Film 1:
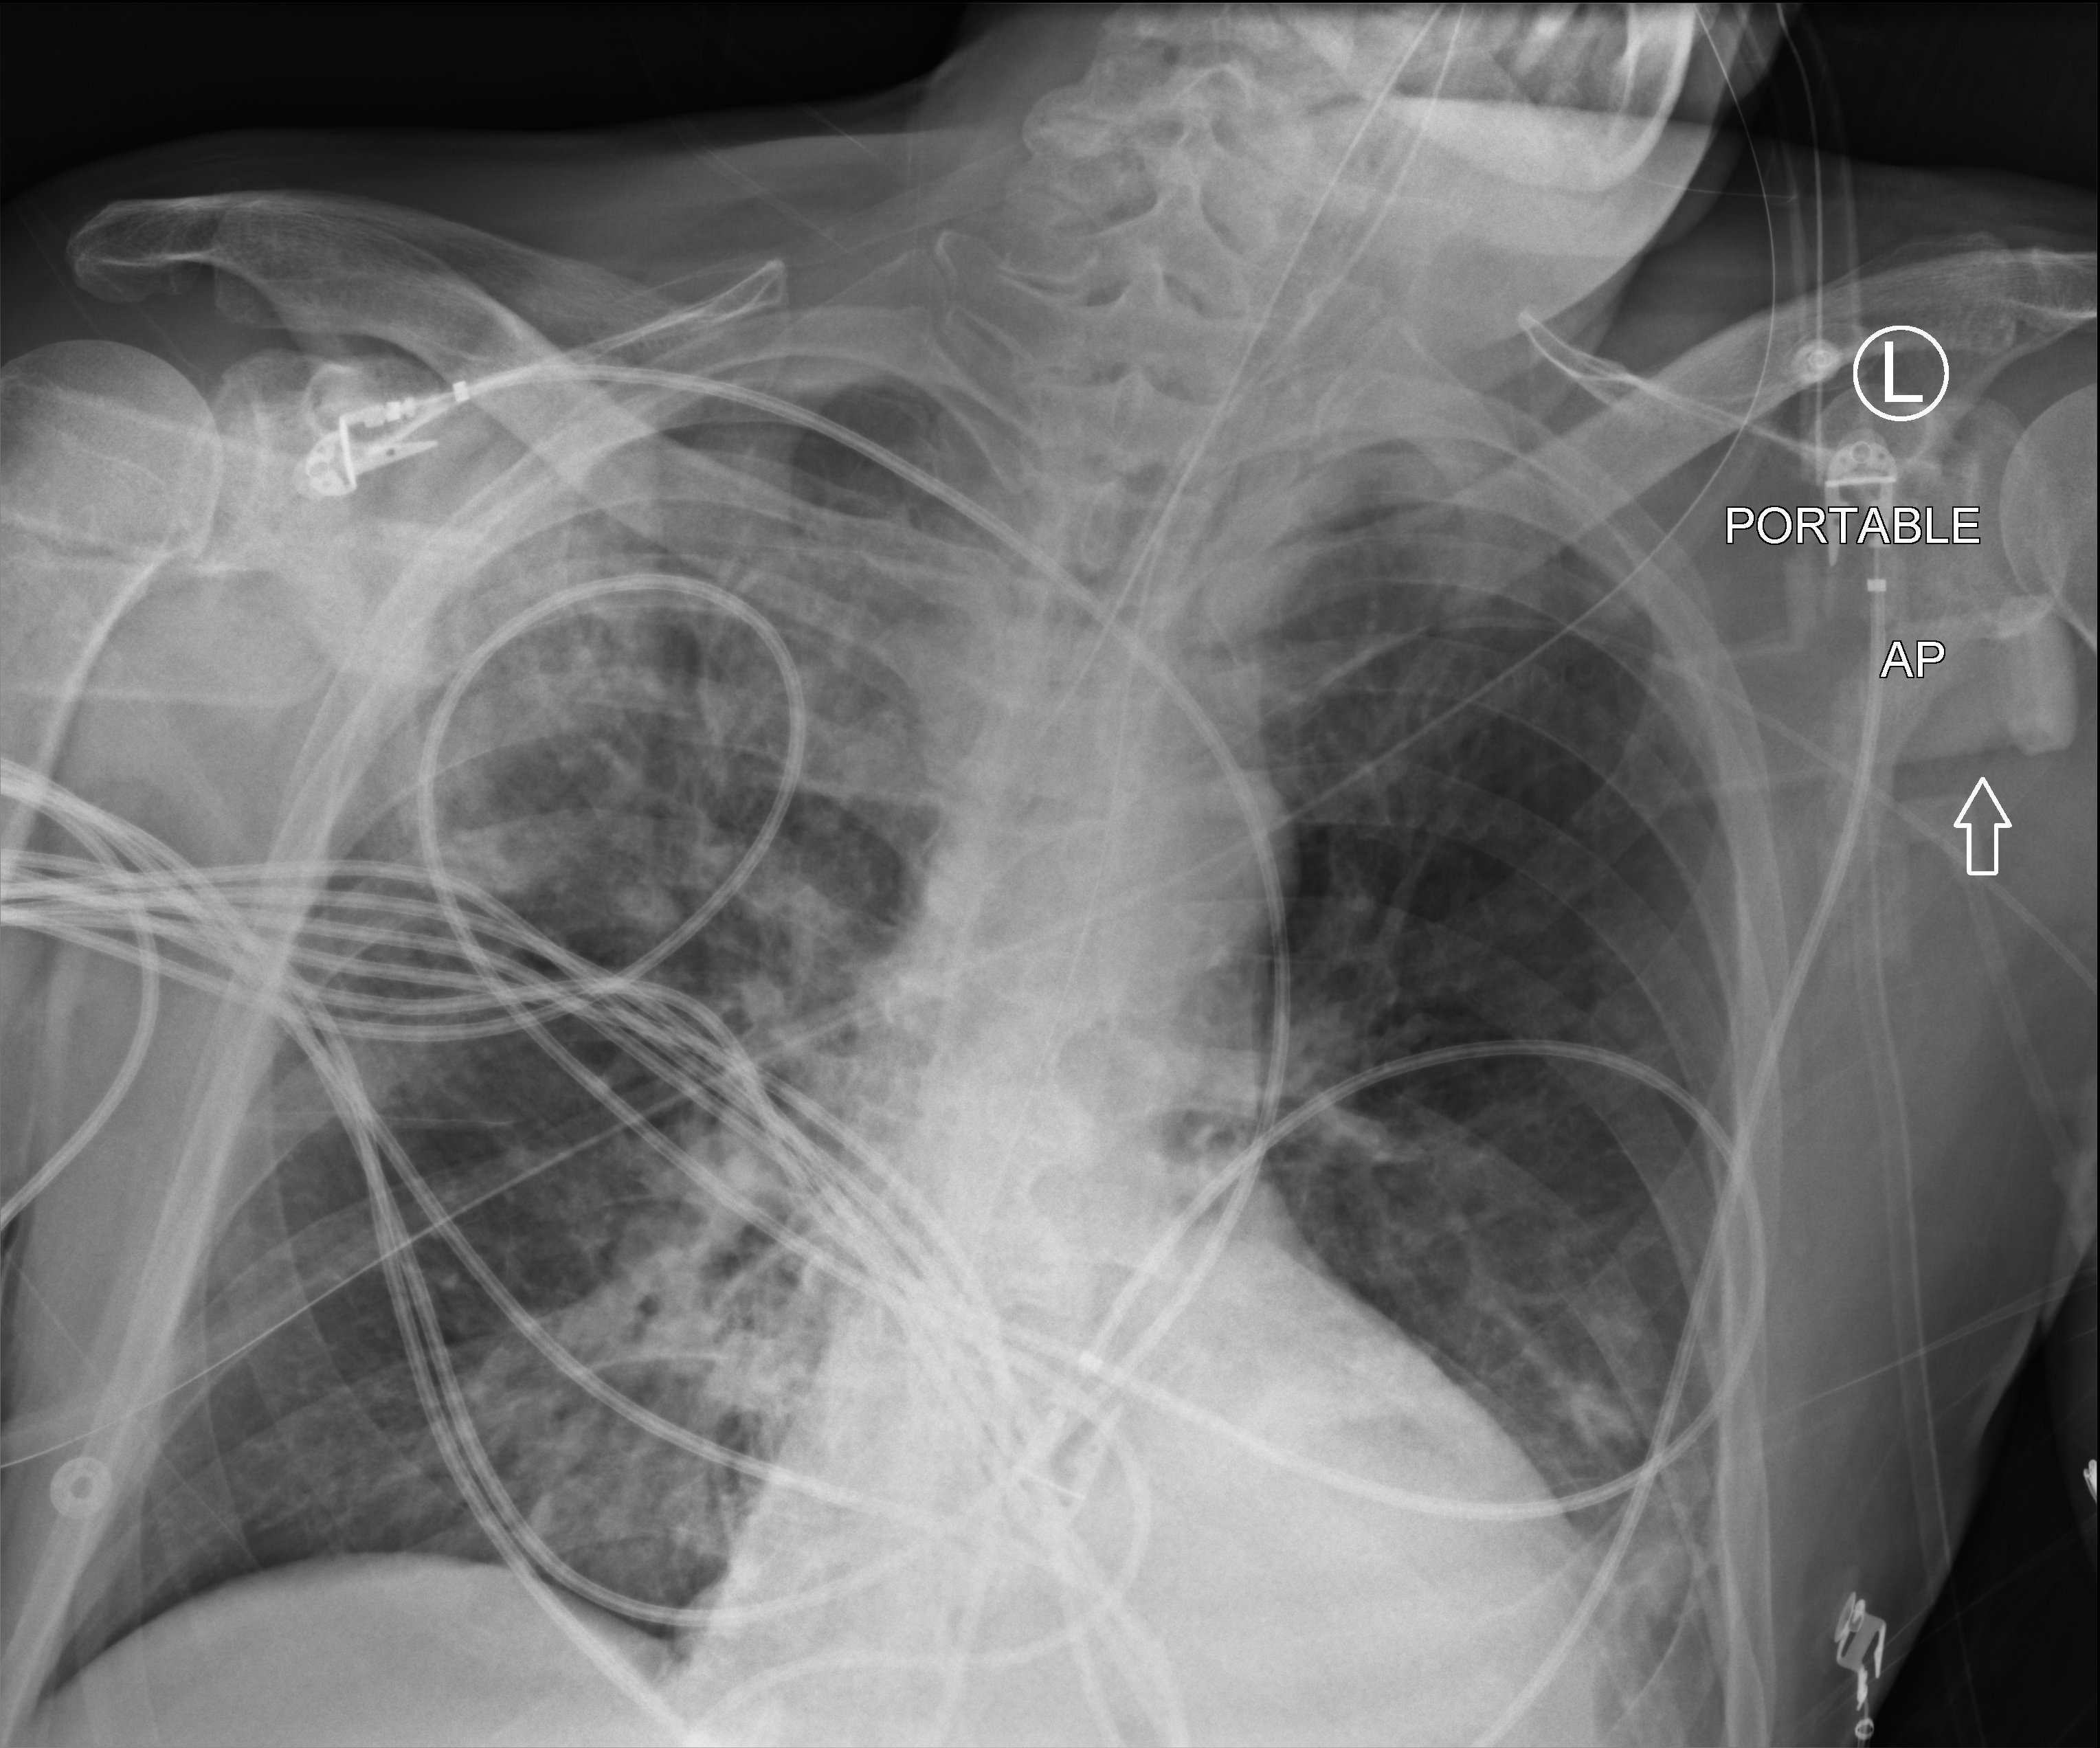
Frontal chest film.
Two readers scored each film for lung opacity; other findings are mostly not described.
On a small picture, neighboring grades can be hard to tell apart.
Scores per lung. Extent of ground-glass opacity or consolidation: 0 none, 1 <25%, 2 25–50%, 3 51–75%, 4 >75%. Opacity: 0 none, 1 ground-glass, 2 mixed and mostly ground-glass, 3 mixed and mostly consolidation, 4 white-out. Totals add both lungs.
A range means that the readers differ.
Right lung extent 3–4, opacity 2; left lung extent 2, opacity 2. Mean totals: extent 5.5 of 8, opacity 4 of 8.
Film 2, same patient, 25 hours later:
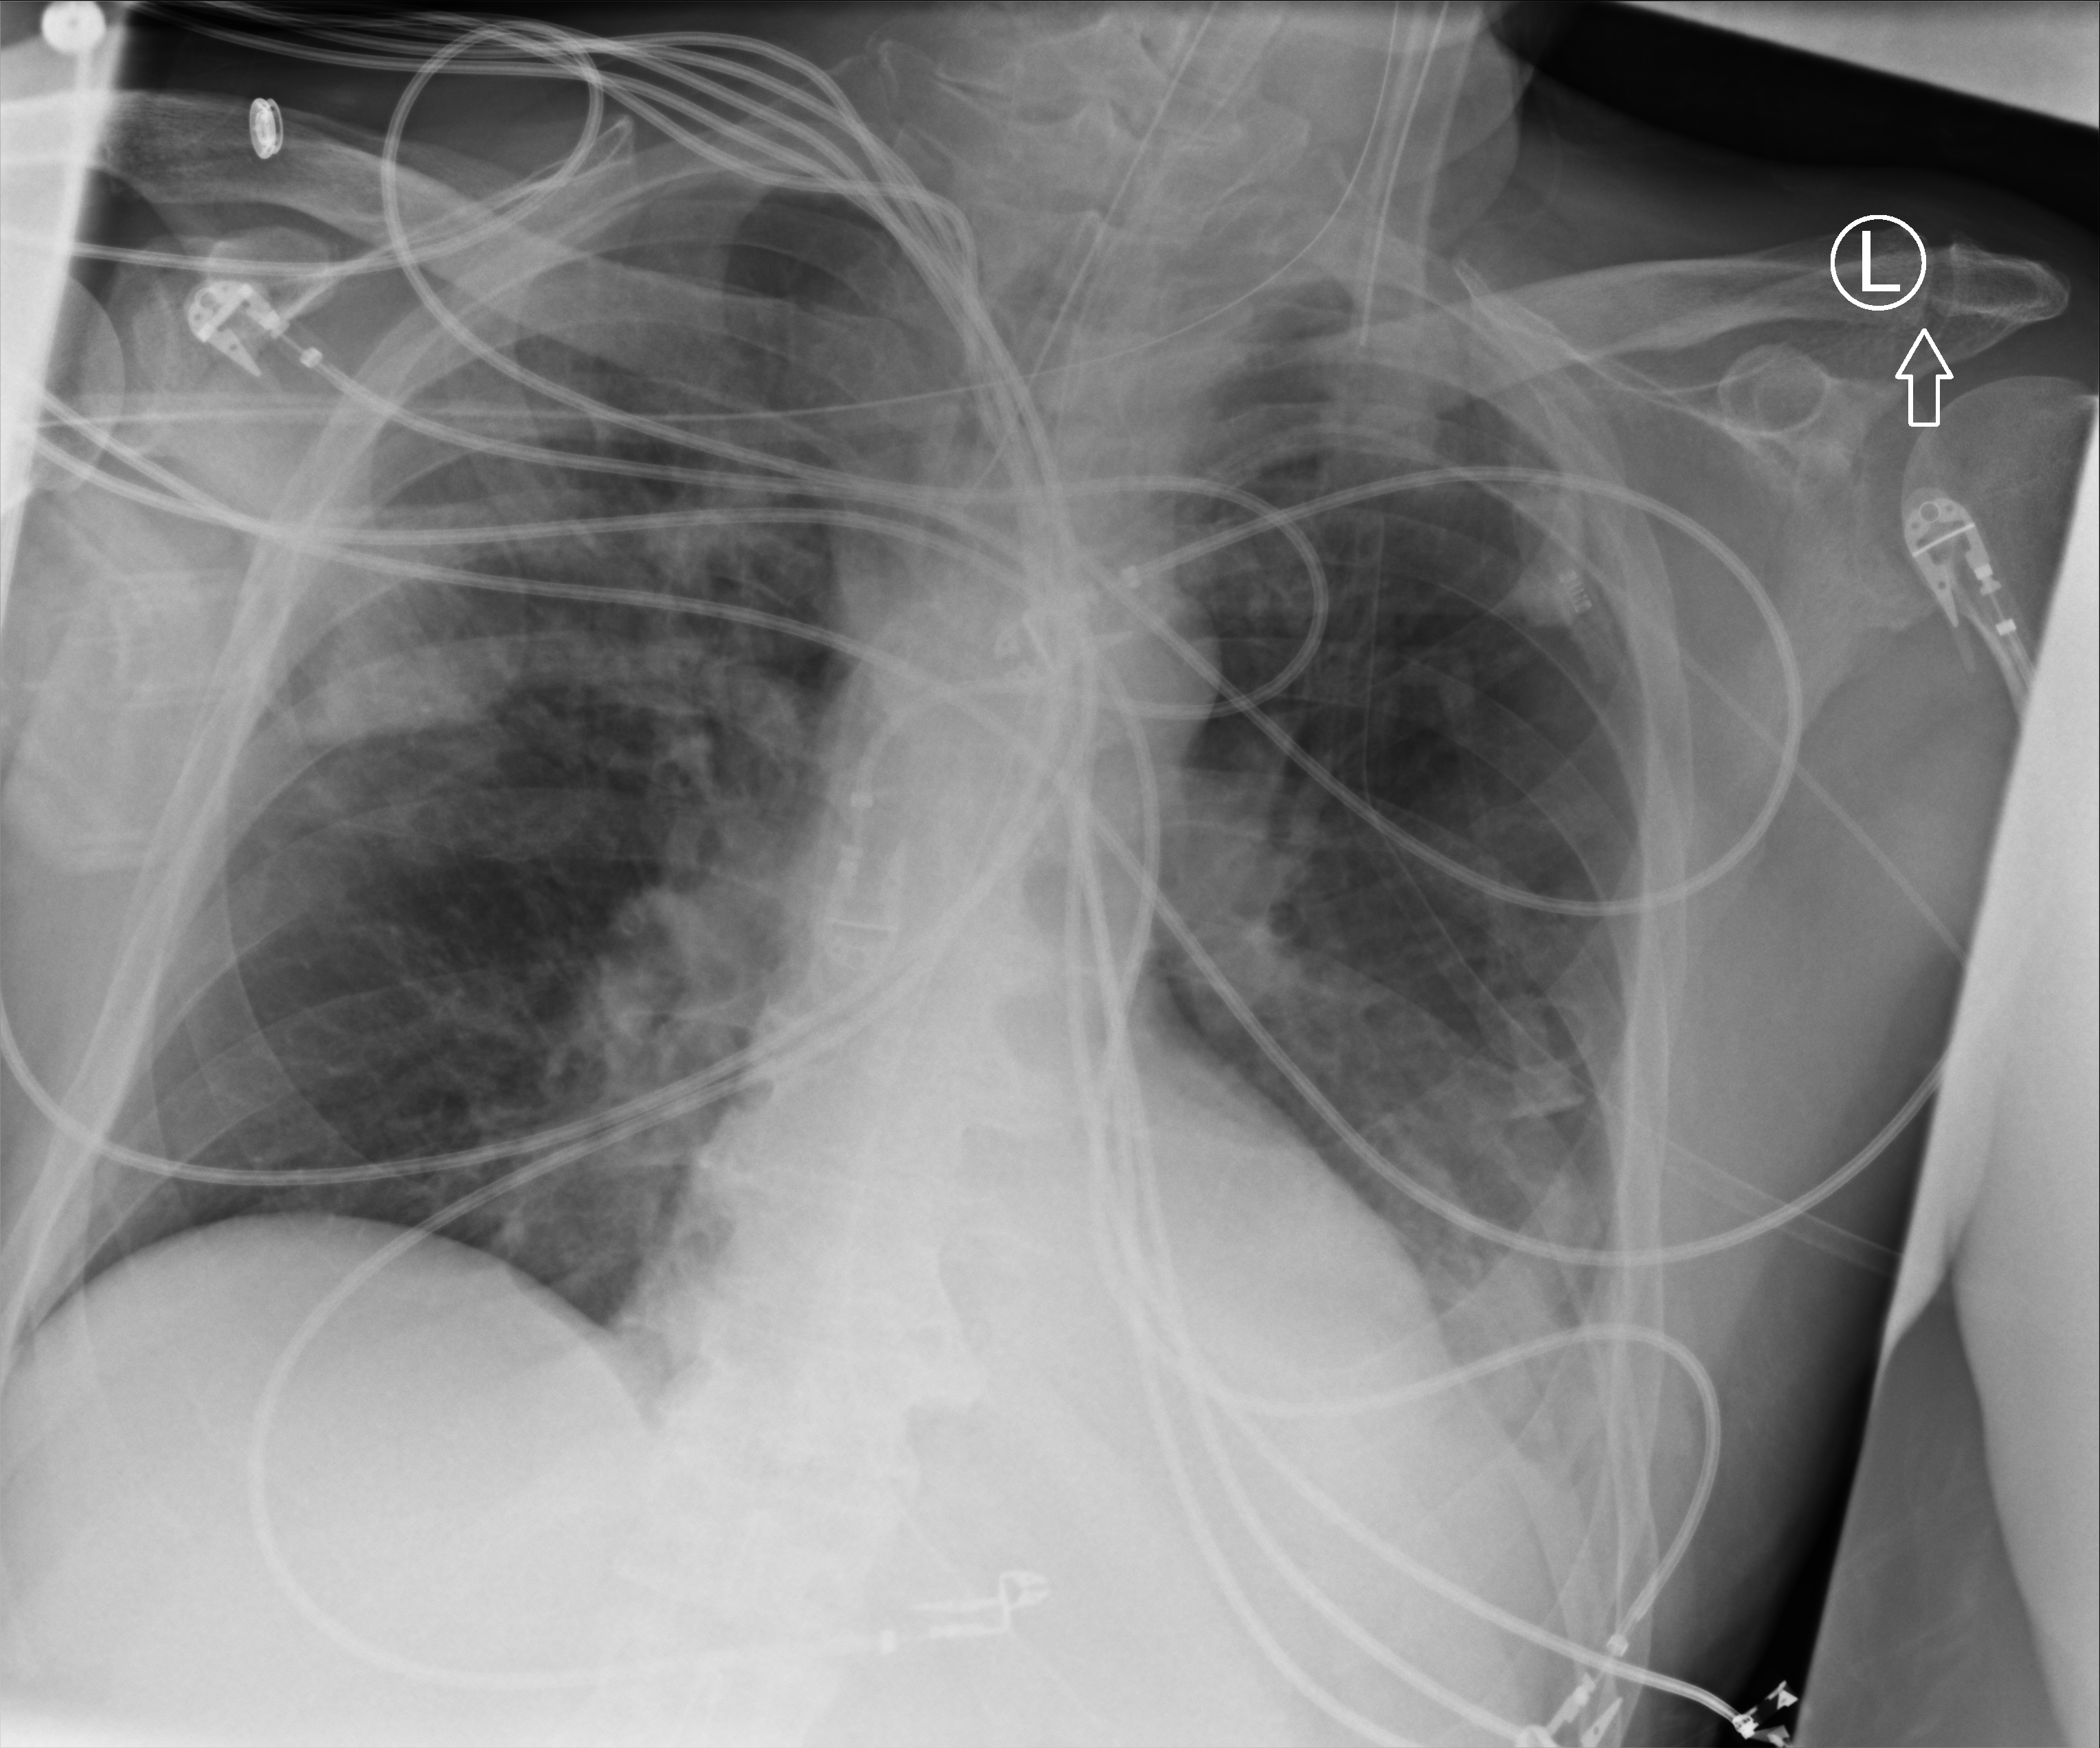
Right lung extent 3, opacity 2; left lung extent 3, opacity 2. Mean totals: extent 6 of 8, opacity 4 of 8.
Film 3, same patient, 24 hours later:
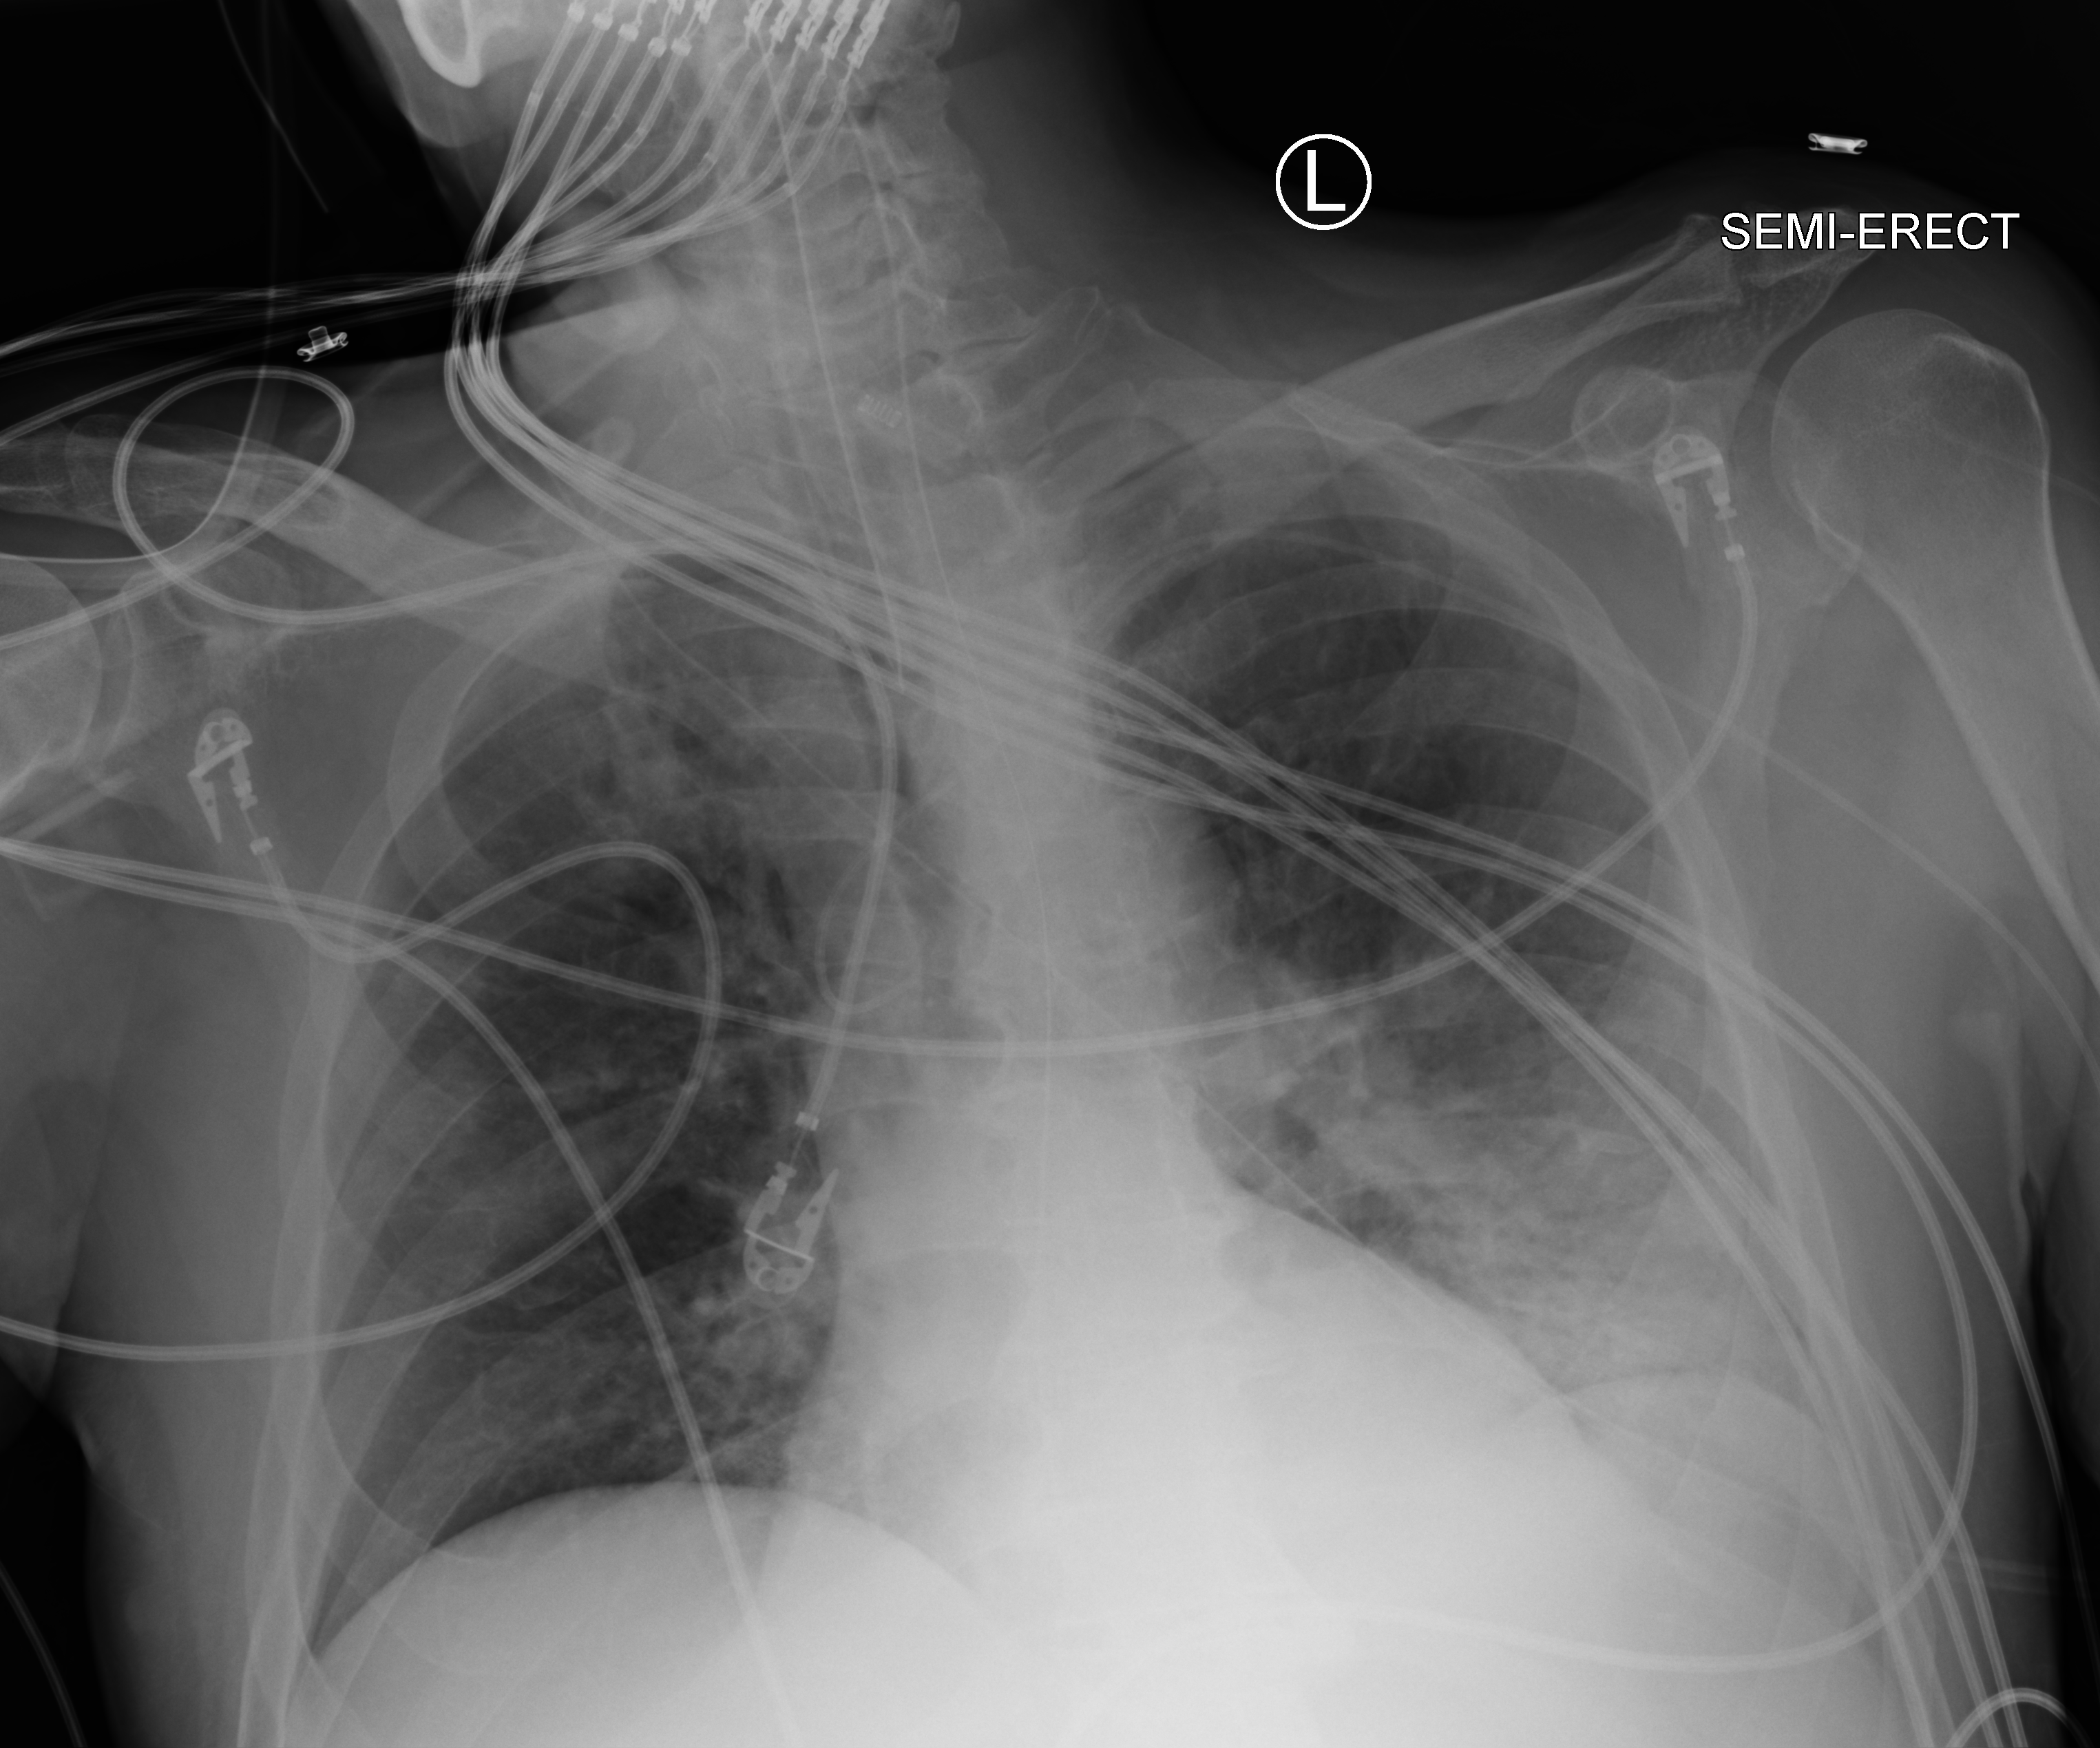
Right lung extent 2–4, opacity 2; left lung extent 3, opacity 2. Mean totals: extent 6 of 8, opacity 4 of 8.
Mean total extent rose from 5.5 of 8 on the first film to 6 on the last.